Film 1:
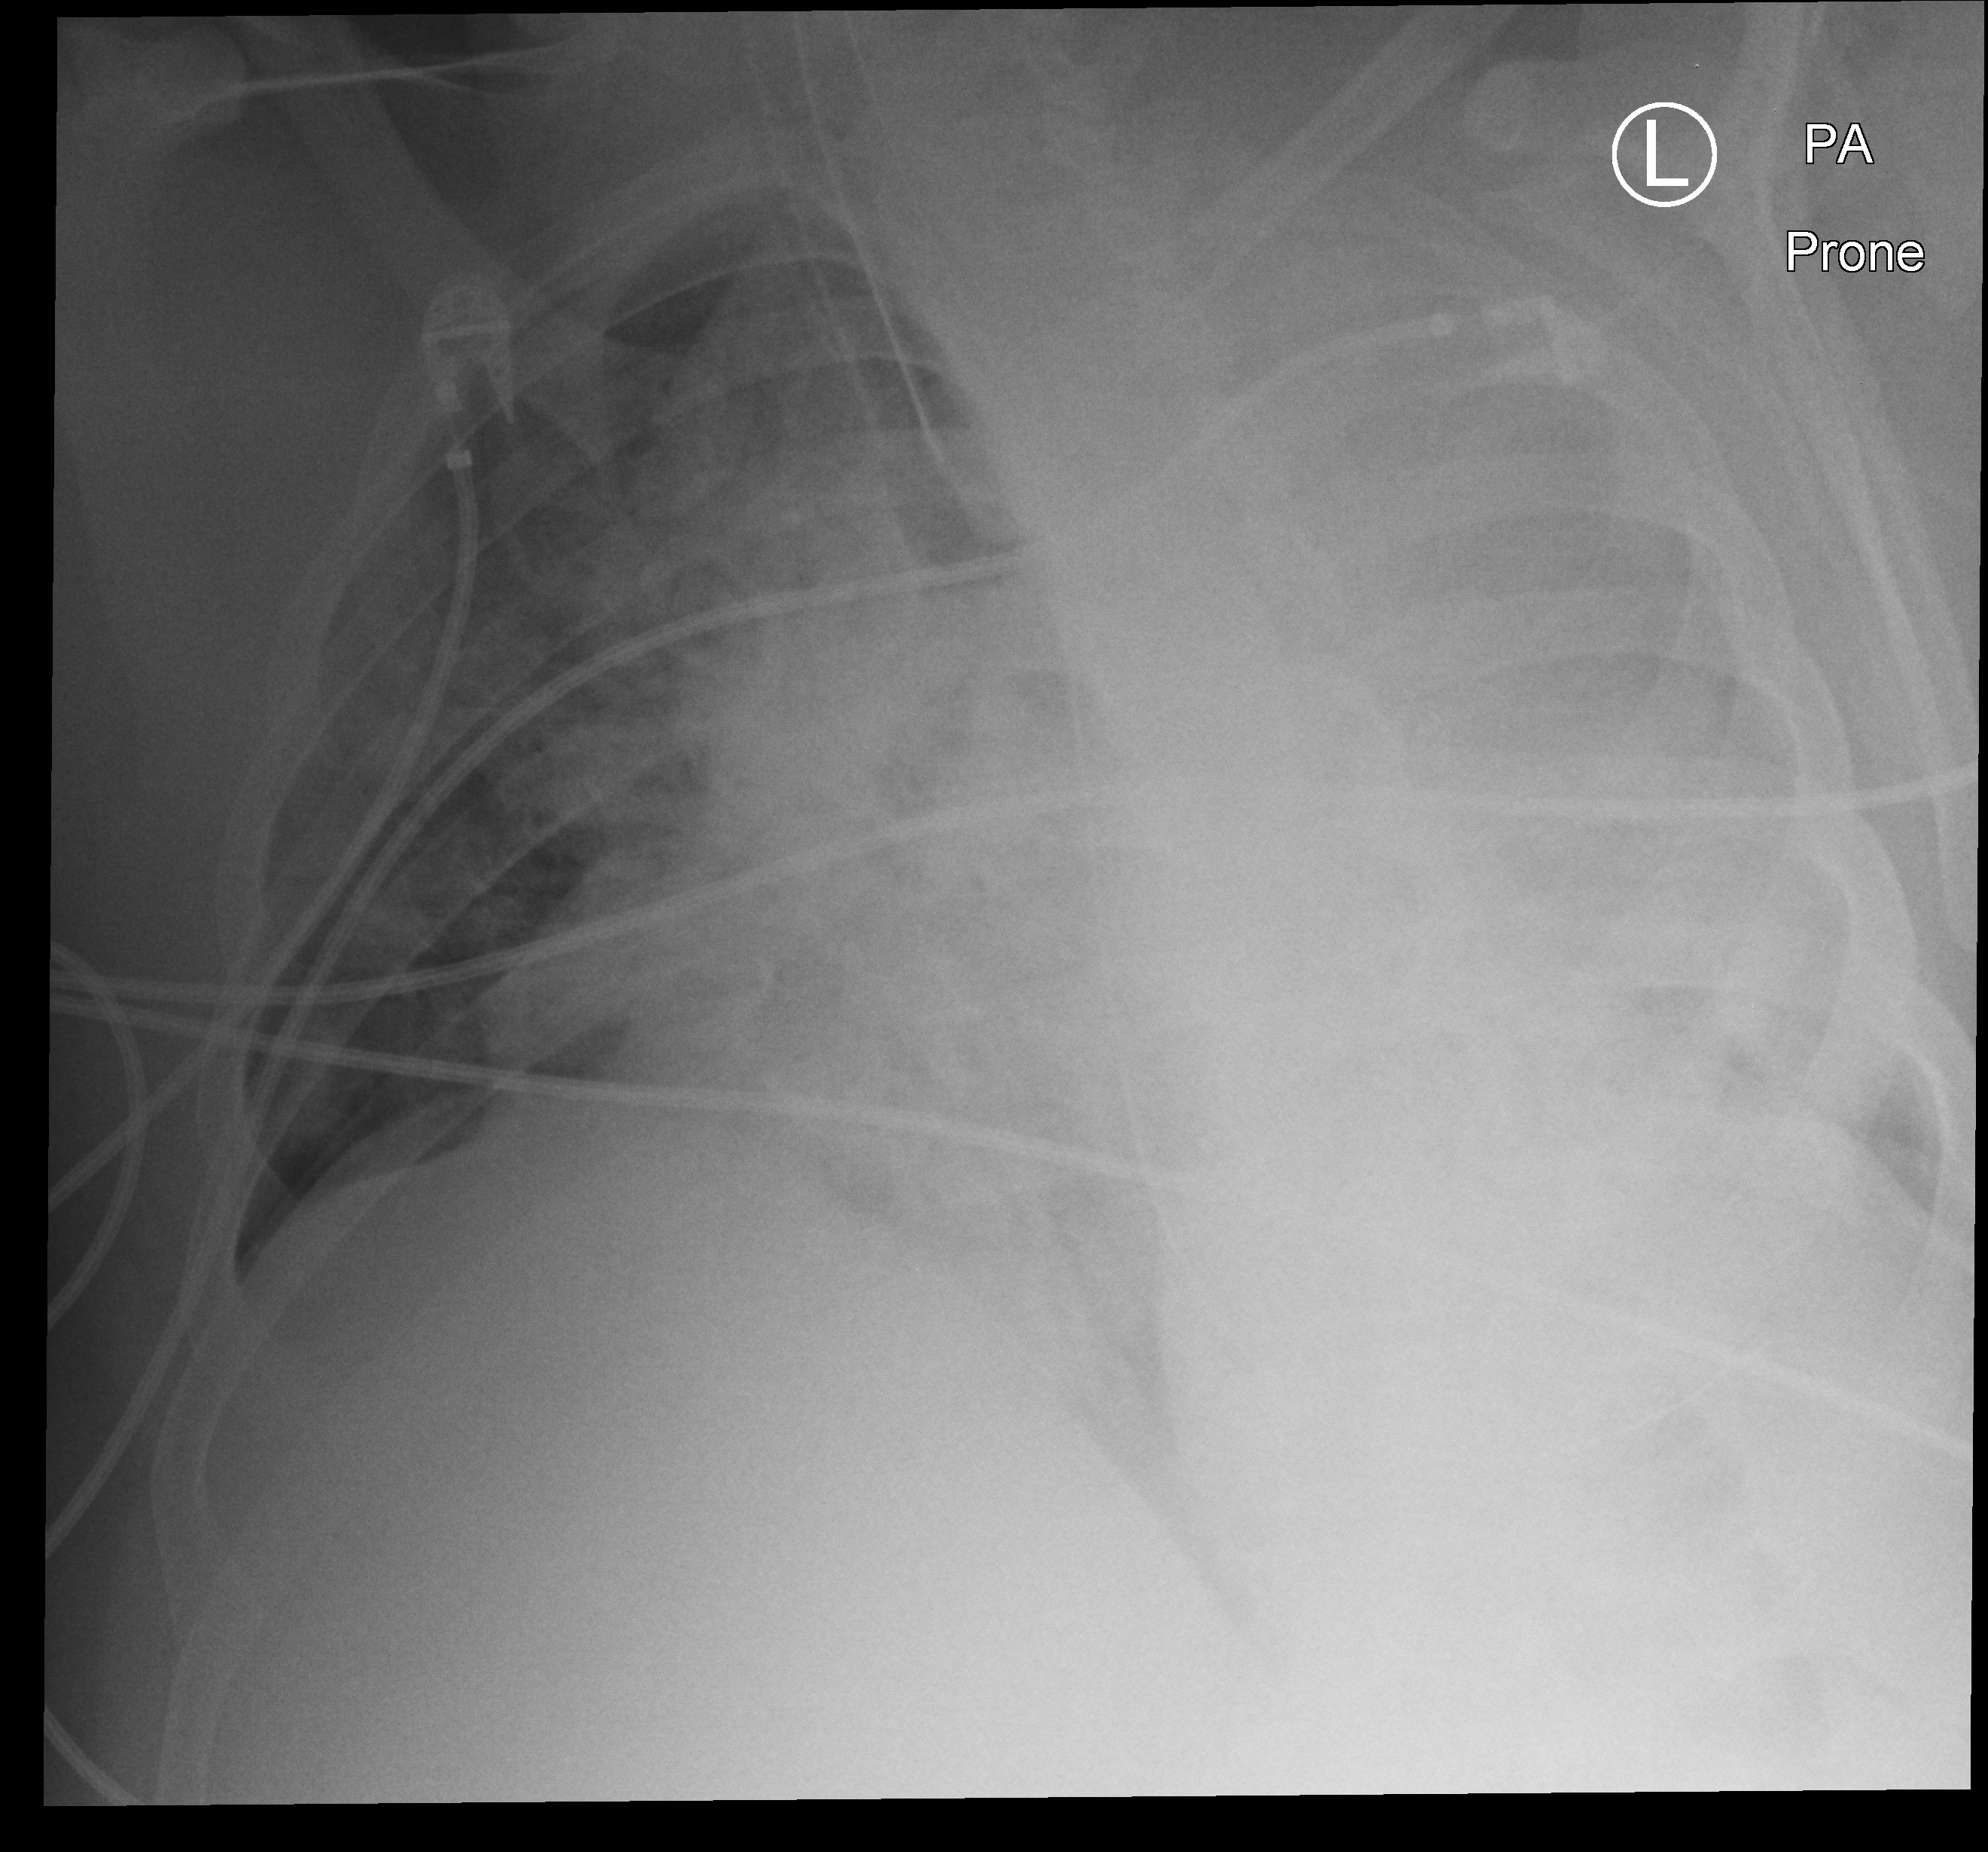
Chest X-ray, frontal view.
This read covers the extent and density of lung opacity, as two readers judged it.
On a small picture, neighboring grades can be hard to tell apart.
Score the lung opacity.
Right lung: one reader saw mixed opacity, mostly consolidation, involving over 75%; the other saw mixed opacity, mostly ground-glass, involving over 75%. Left lung: the densest grade of opacity (grade 4, white-out), involving over 75%.
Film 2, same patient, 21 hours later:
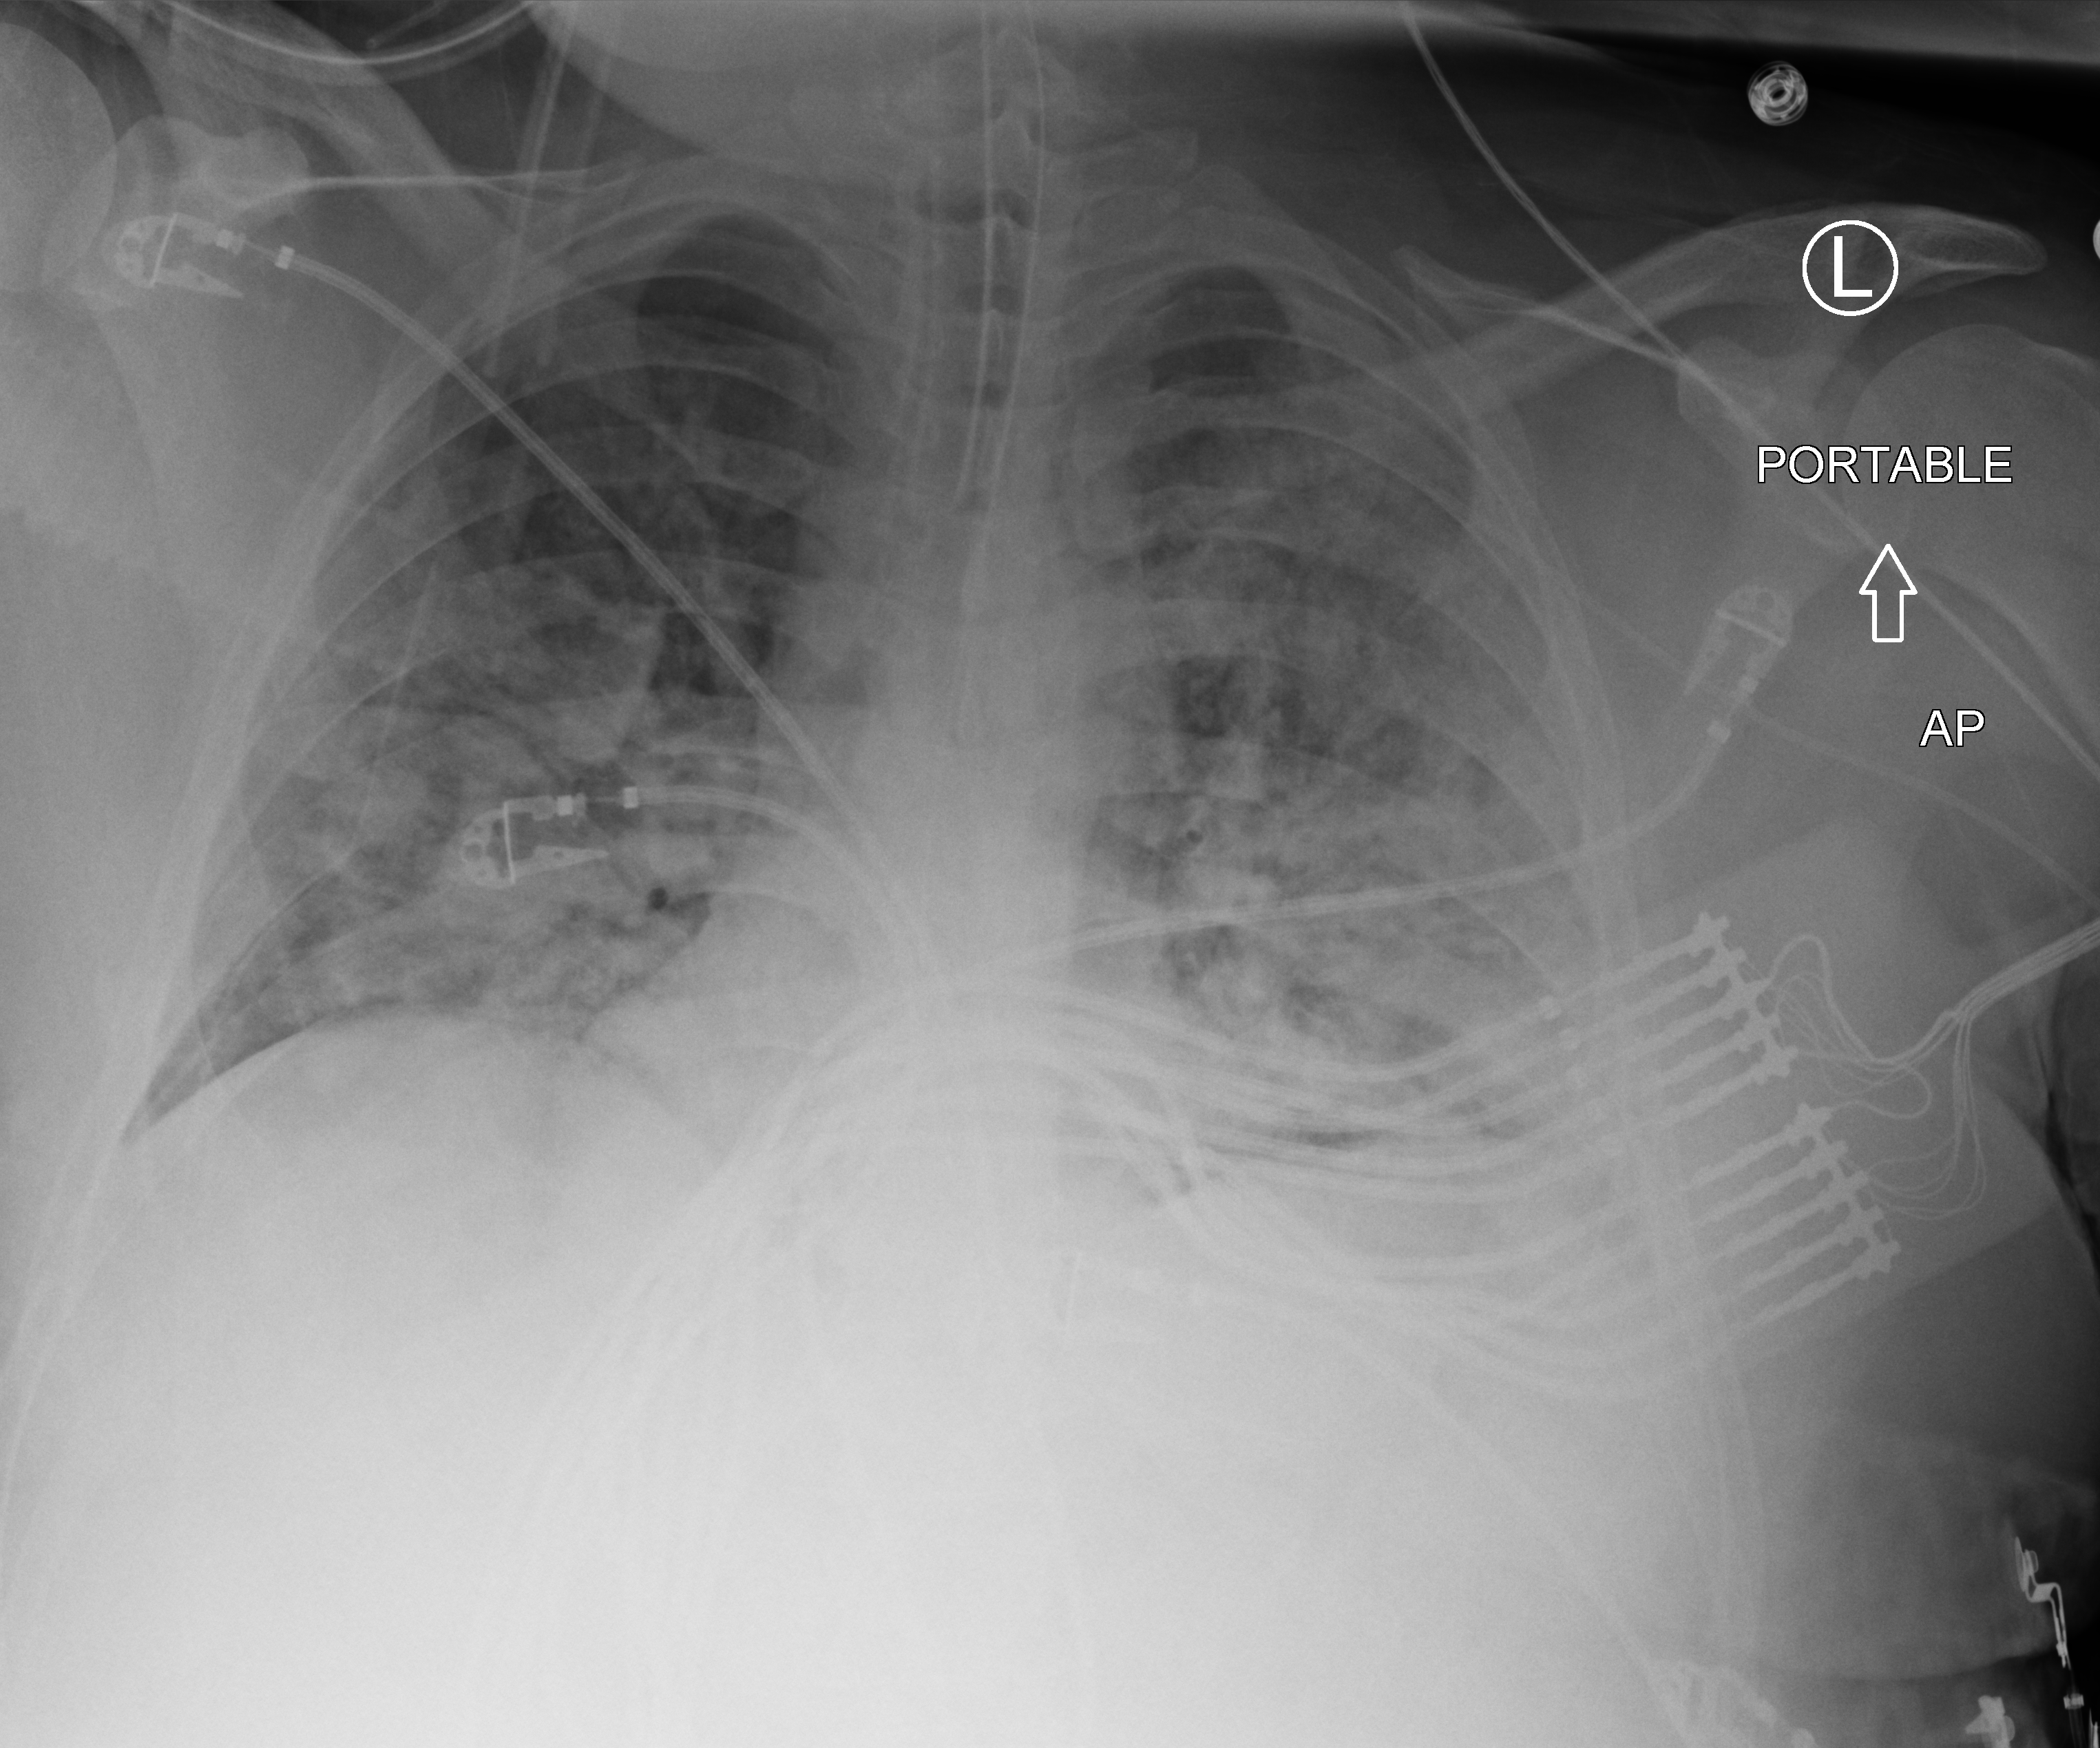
Right lung: mixed opacity, mostly consolidation, involving over 75%. Left lung: mixed opacity, mostly consolidation, involving over 75%.
The first and last films have the same mean total extent, 8 of 8.